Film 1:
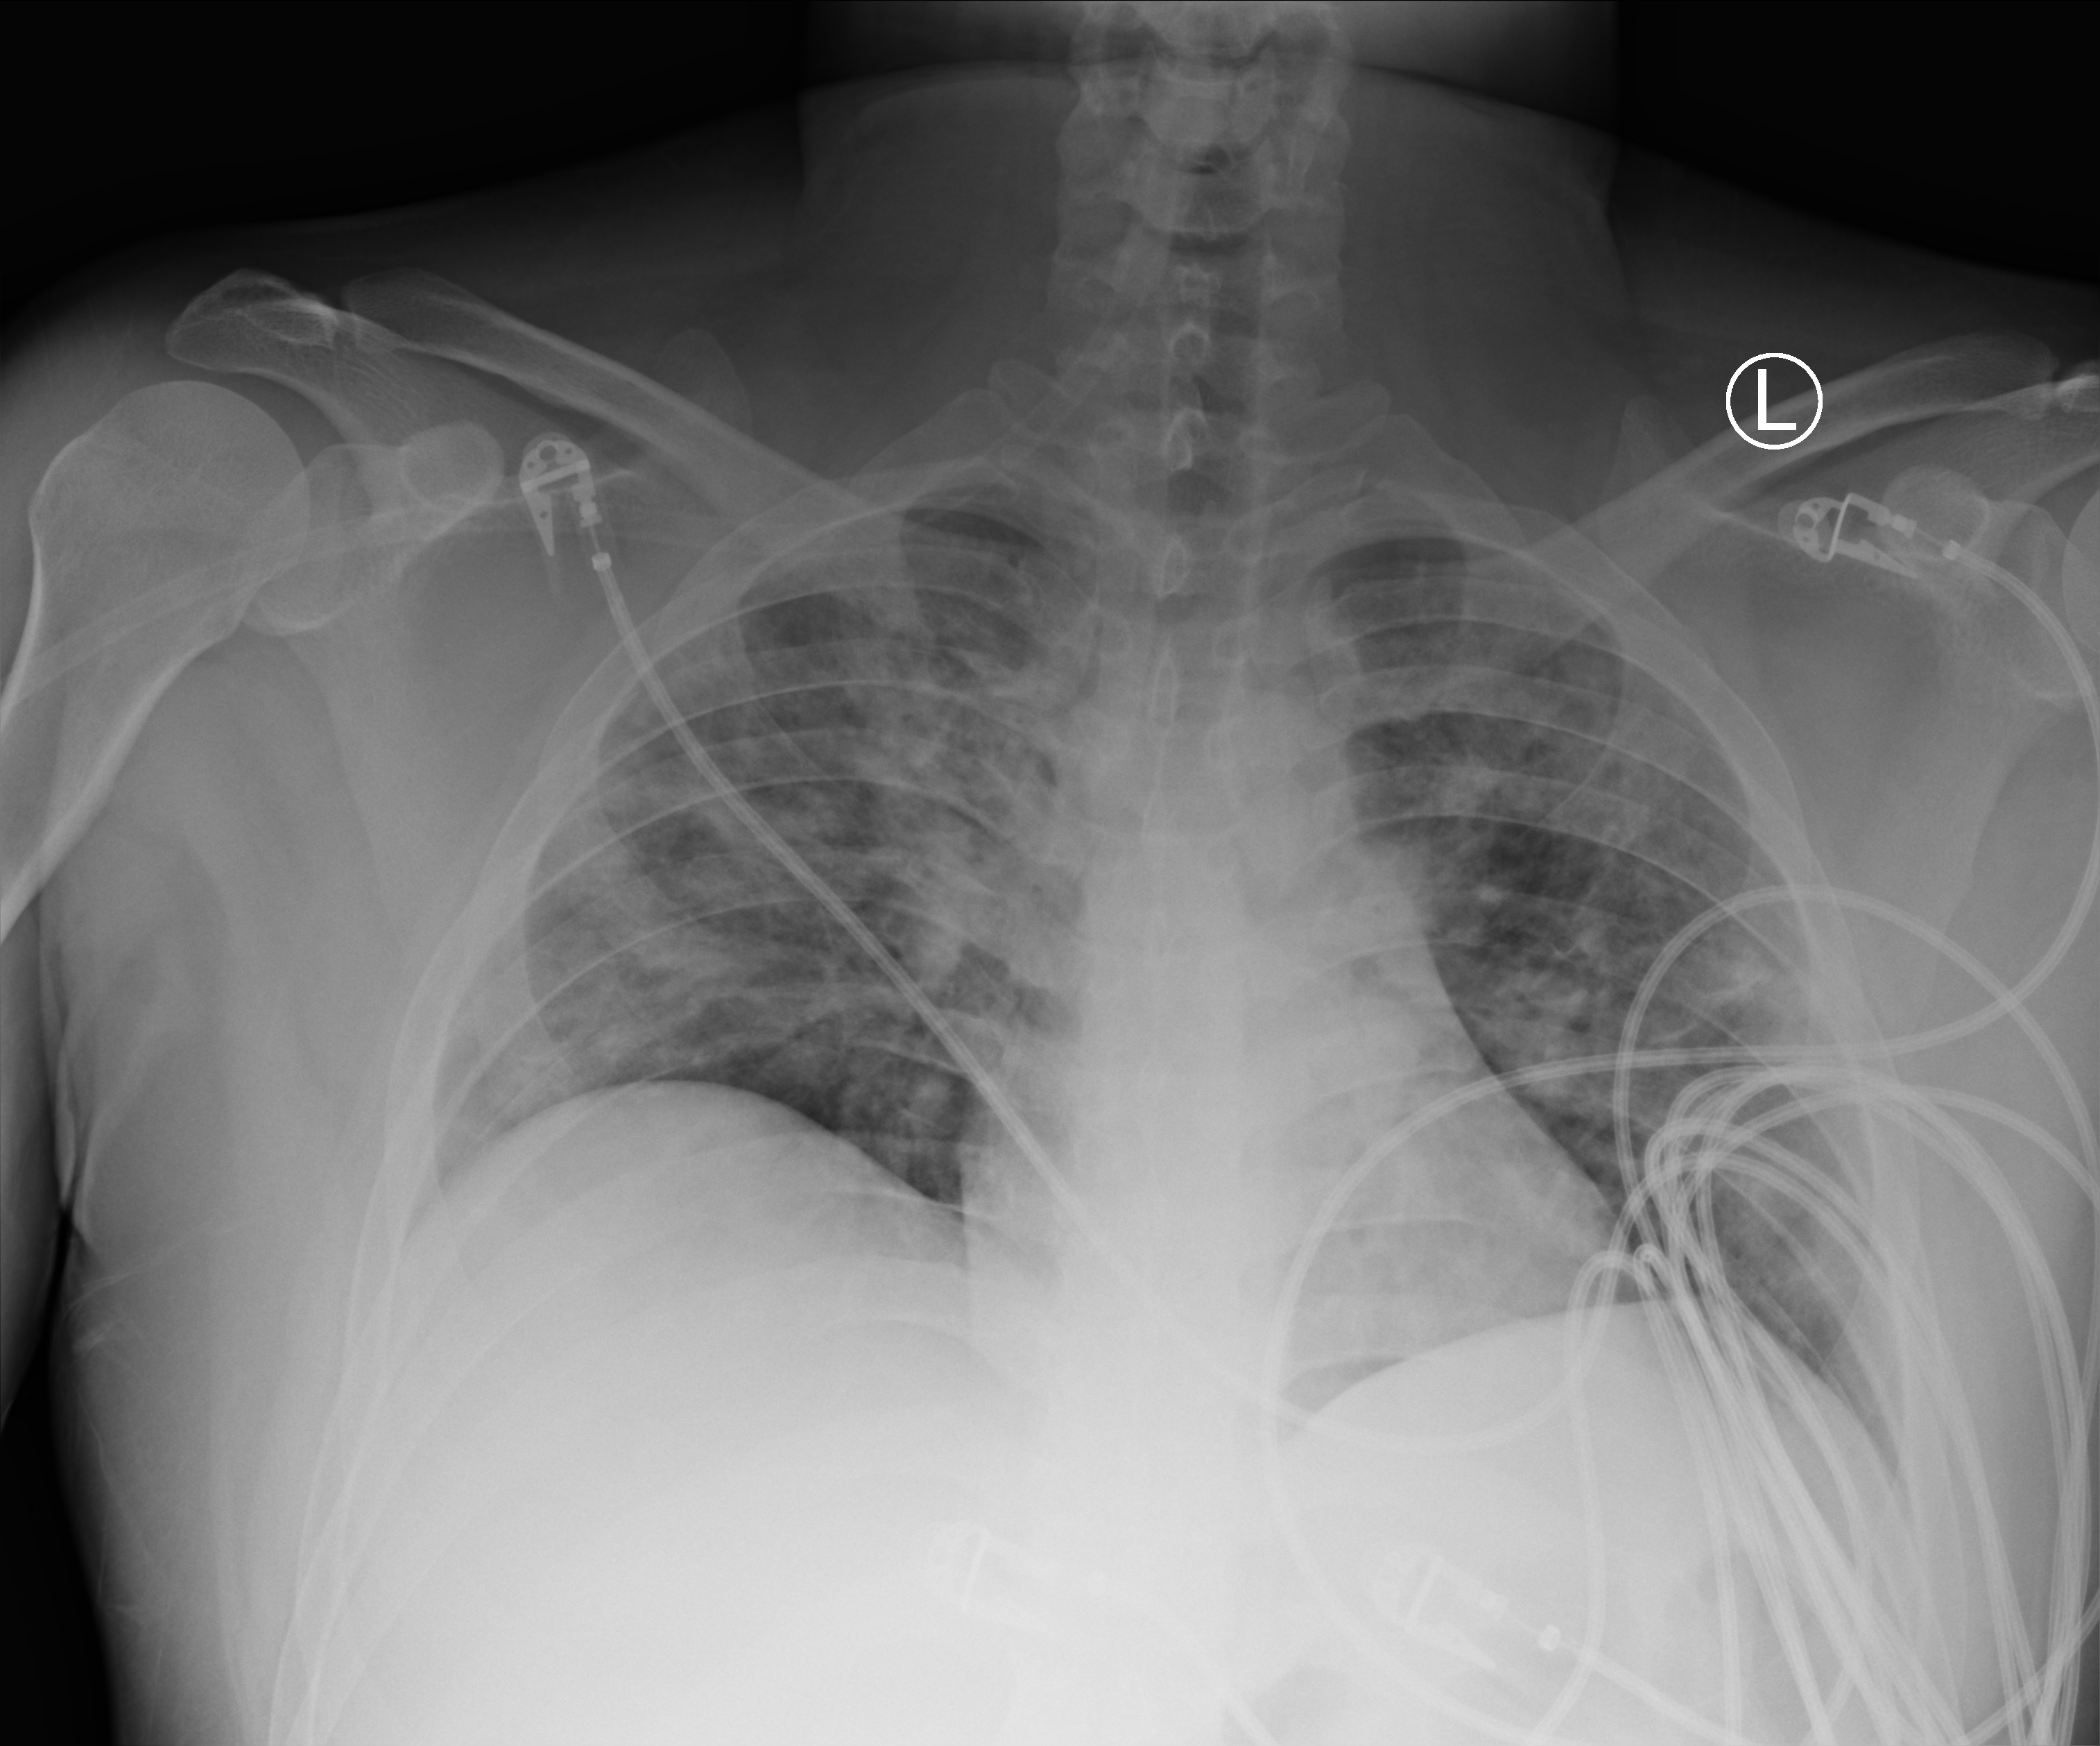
Frontal chest film.
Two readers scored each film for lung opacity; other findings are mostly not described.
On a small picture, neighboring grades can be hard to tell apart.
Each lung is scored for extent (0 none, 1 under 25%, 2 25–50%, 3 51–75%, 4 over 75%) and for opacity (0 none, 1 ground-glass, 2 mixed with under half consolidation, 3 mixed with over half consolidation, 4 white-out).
Reader 1: extent right 4, left 4 (total 8); opacity right 3, left 3 (total 6).
Reader 2: extent right 4, left 4 (total 8); opacity right 3, left 3 (total 6).
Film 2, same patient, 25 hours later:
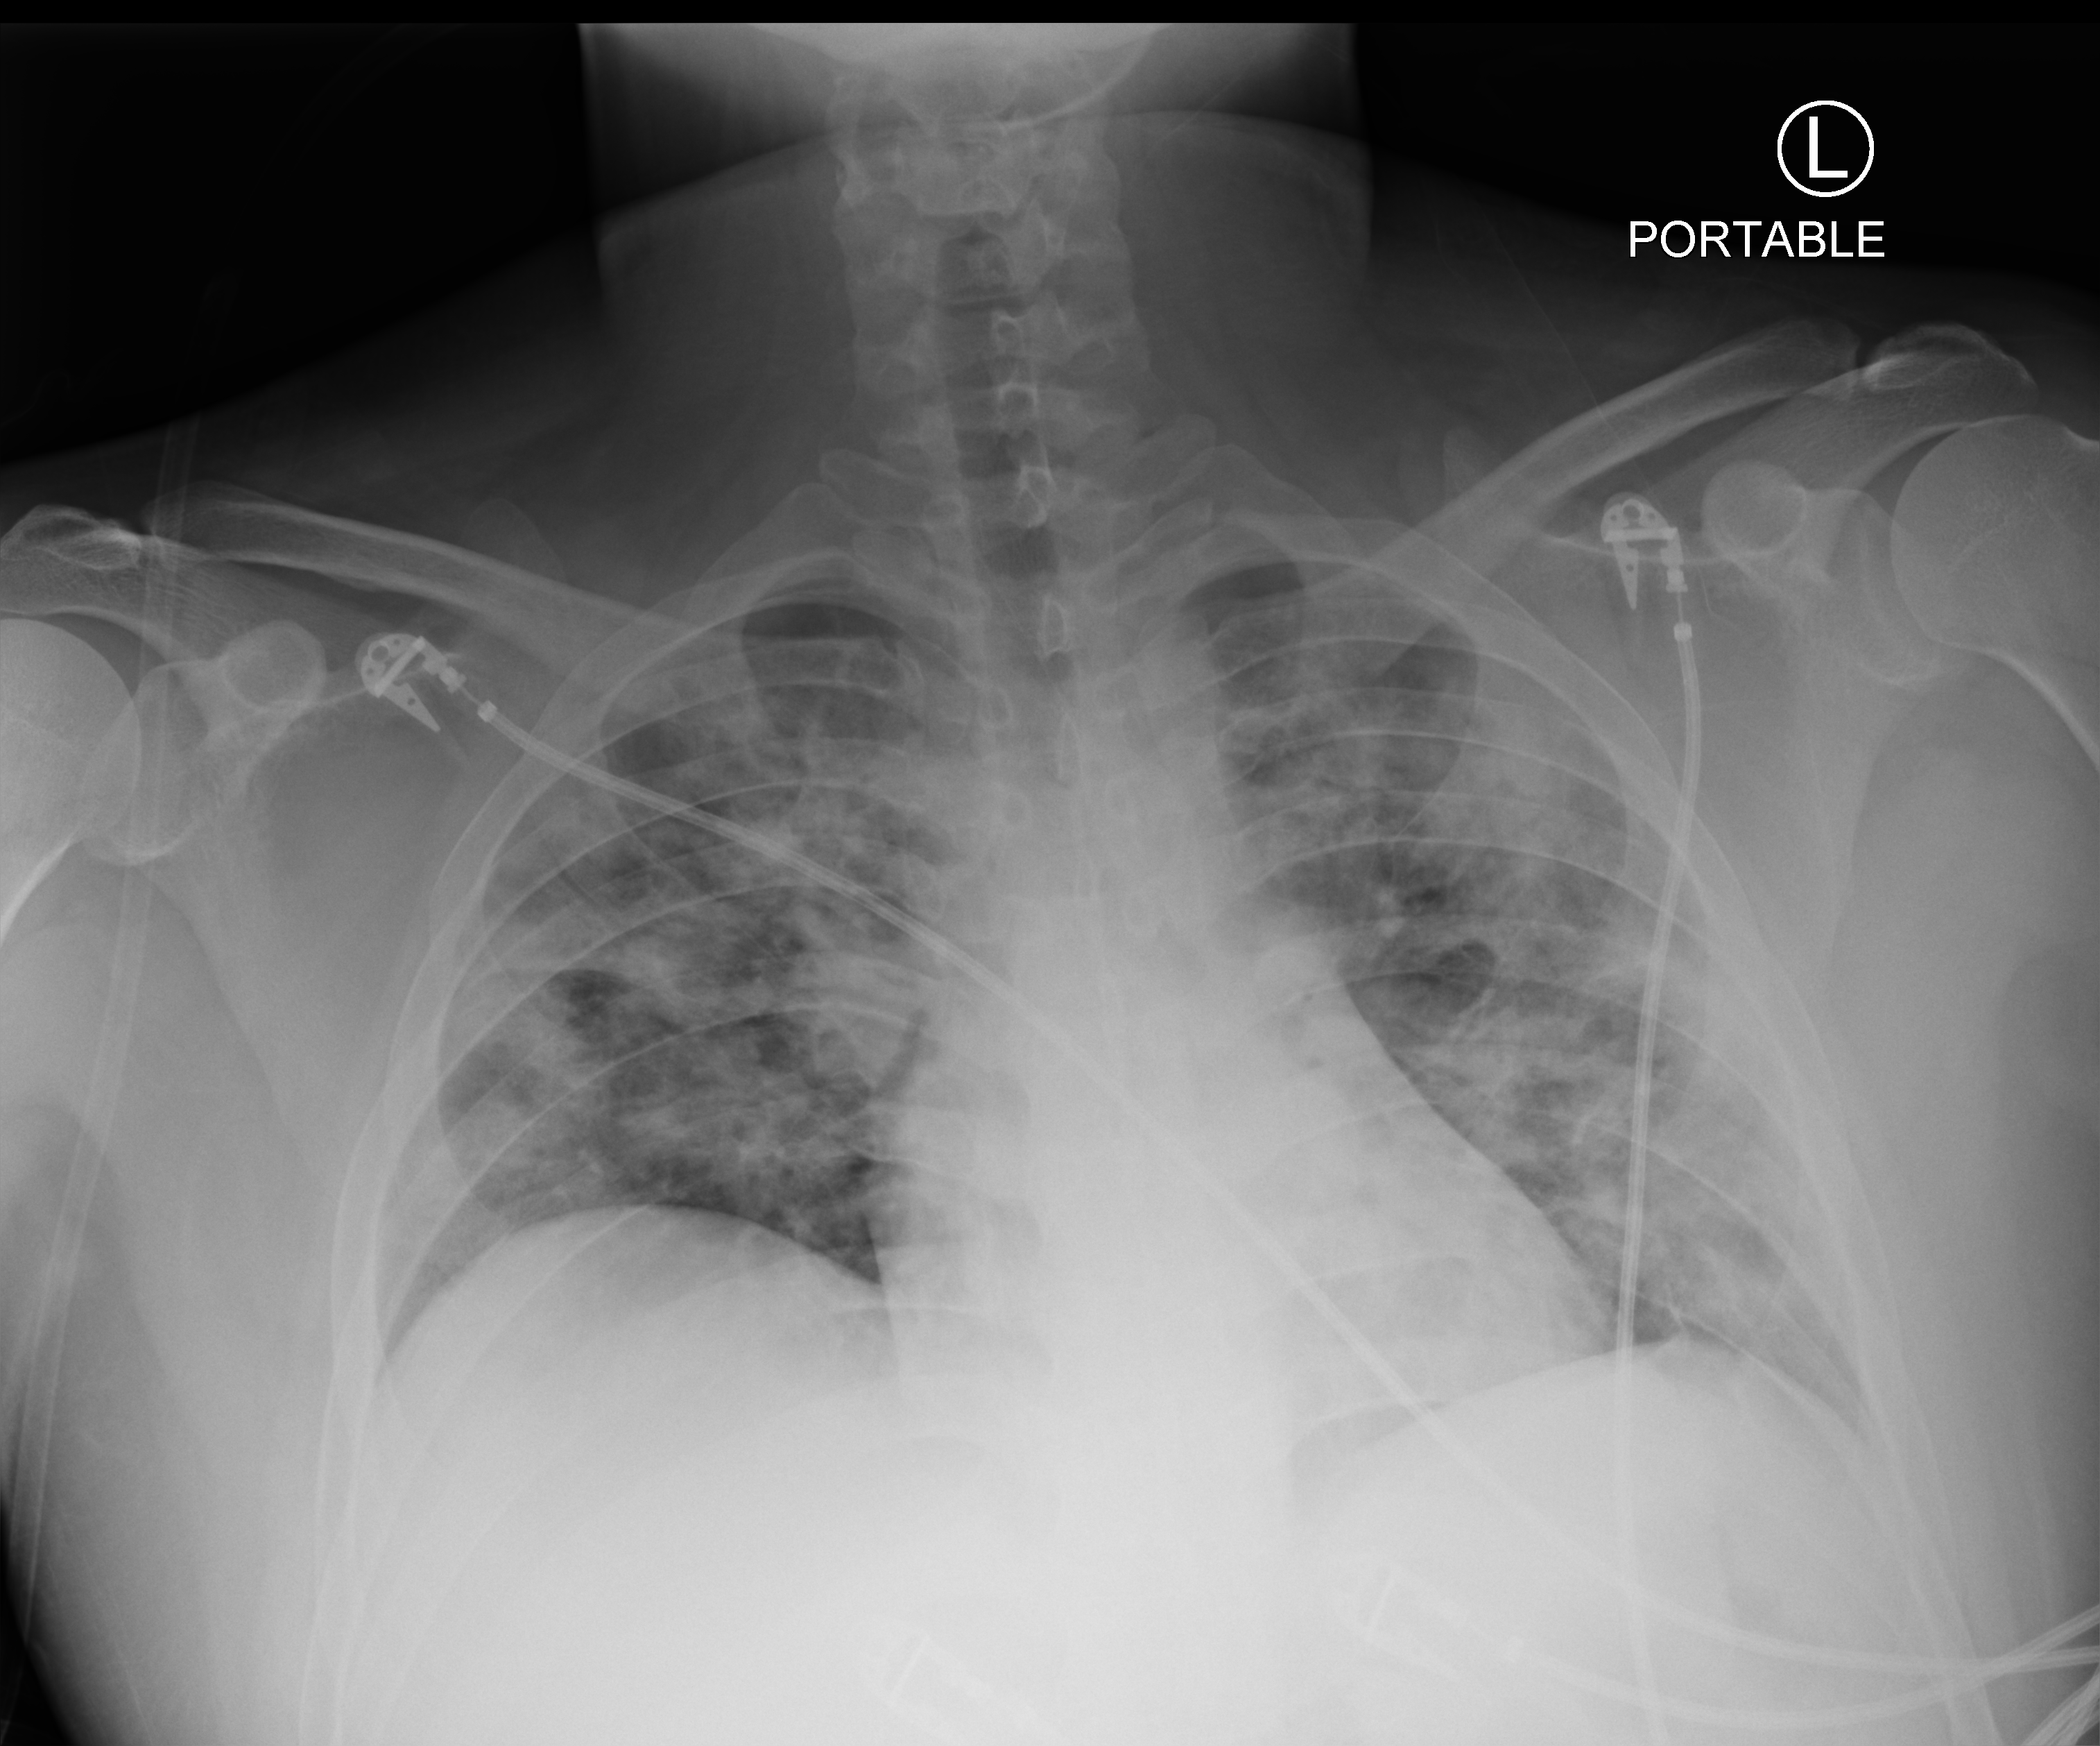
Reader 1: extent right 4, left 4 (total 8); opacity right 3, left 3 (total 6).
Reader 2: extent right 4, left 4 (total 8); opacity right 3, left 3 (total 6).
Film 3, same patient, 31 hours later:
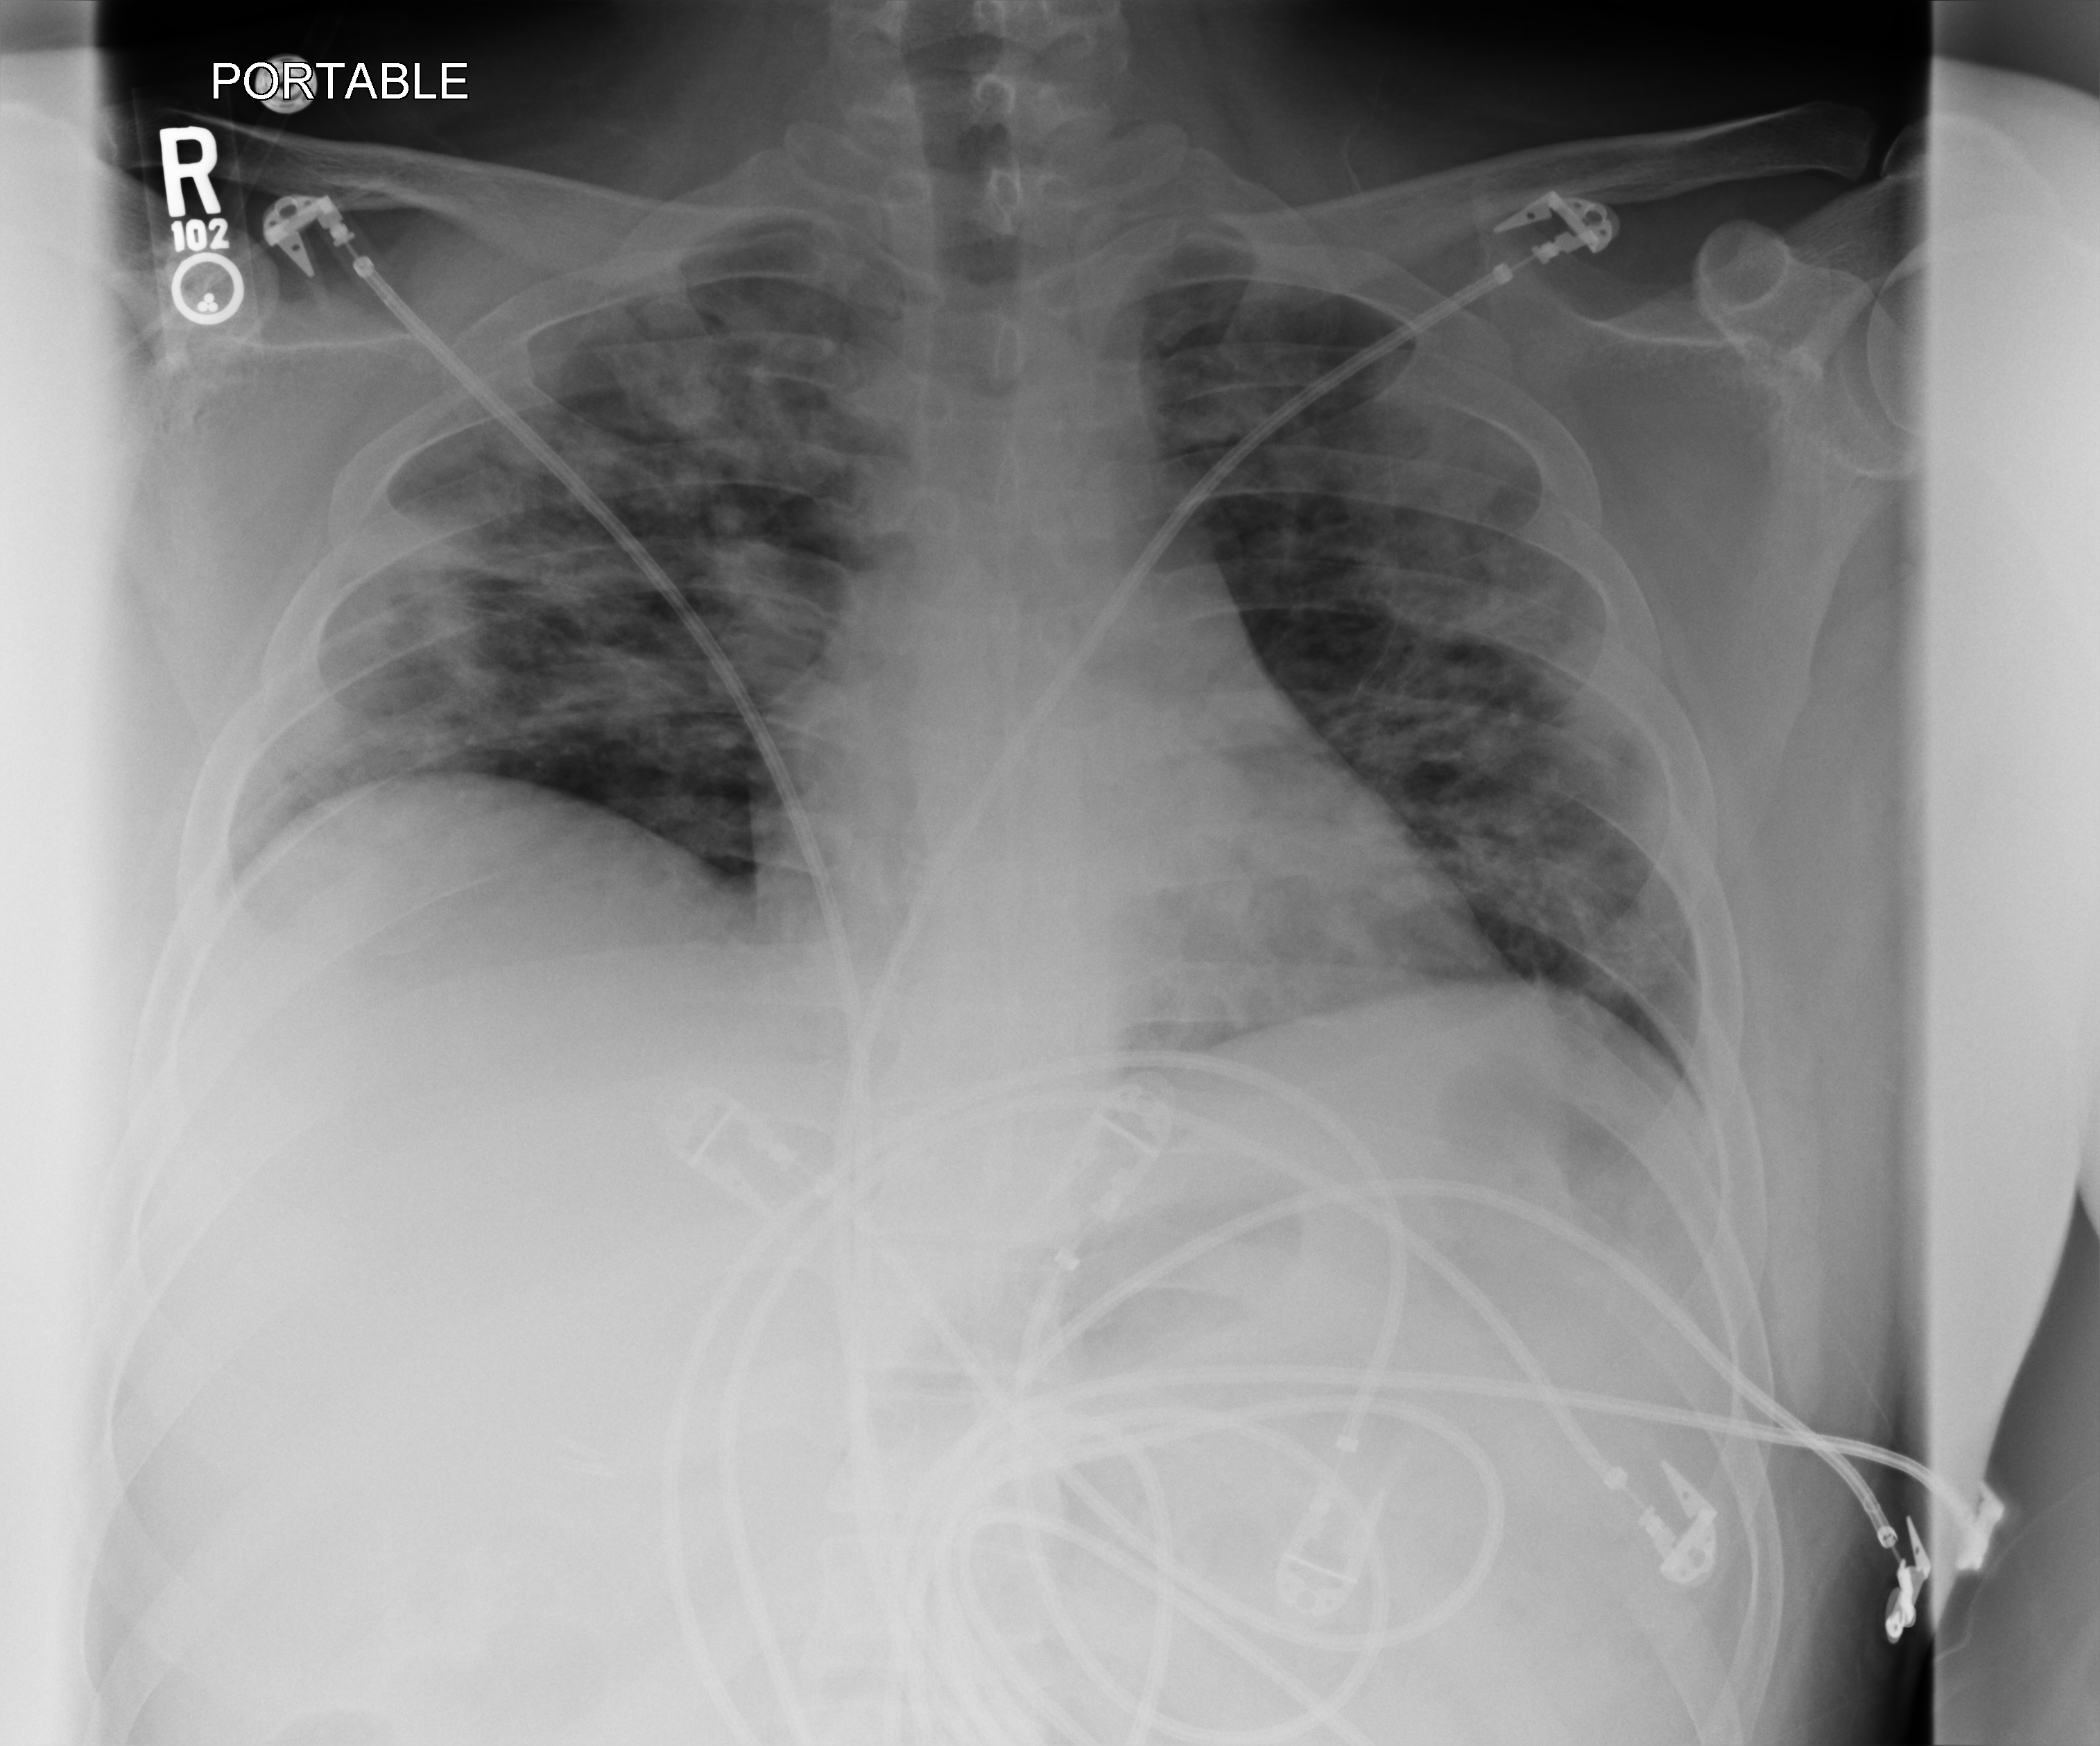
Reader 1: extent right 4, left 4 (total 8); opacity right 3, left 3 (total 6).
Reader 2: extent right 4, left 4 (total 8); opacity right 3, left 3 (total 6).
The first and last films have the same mean total extent, 8 of 8.